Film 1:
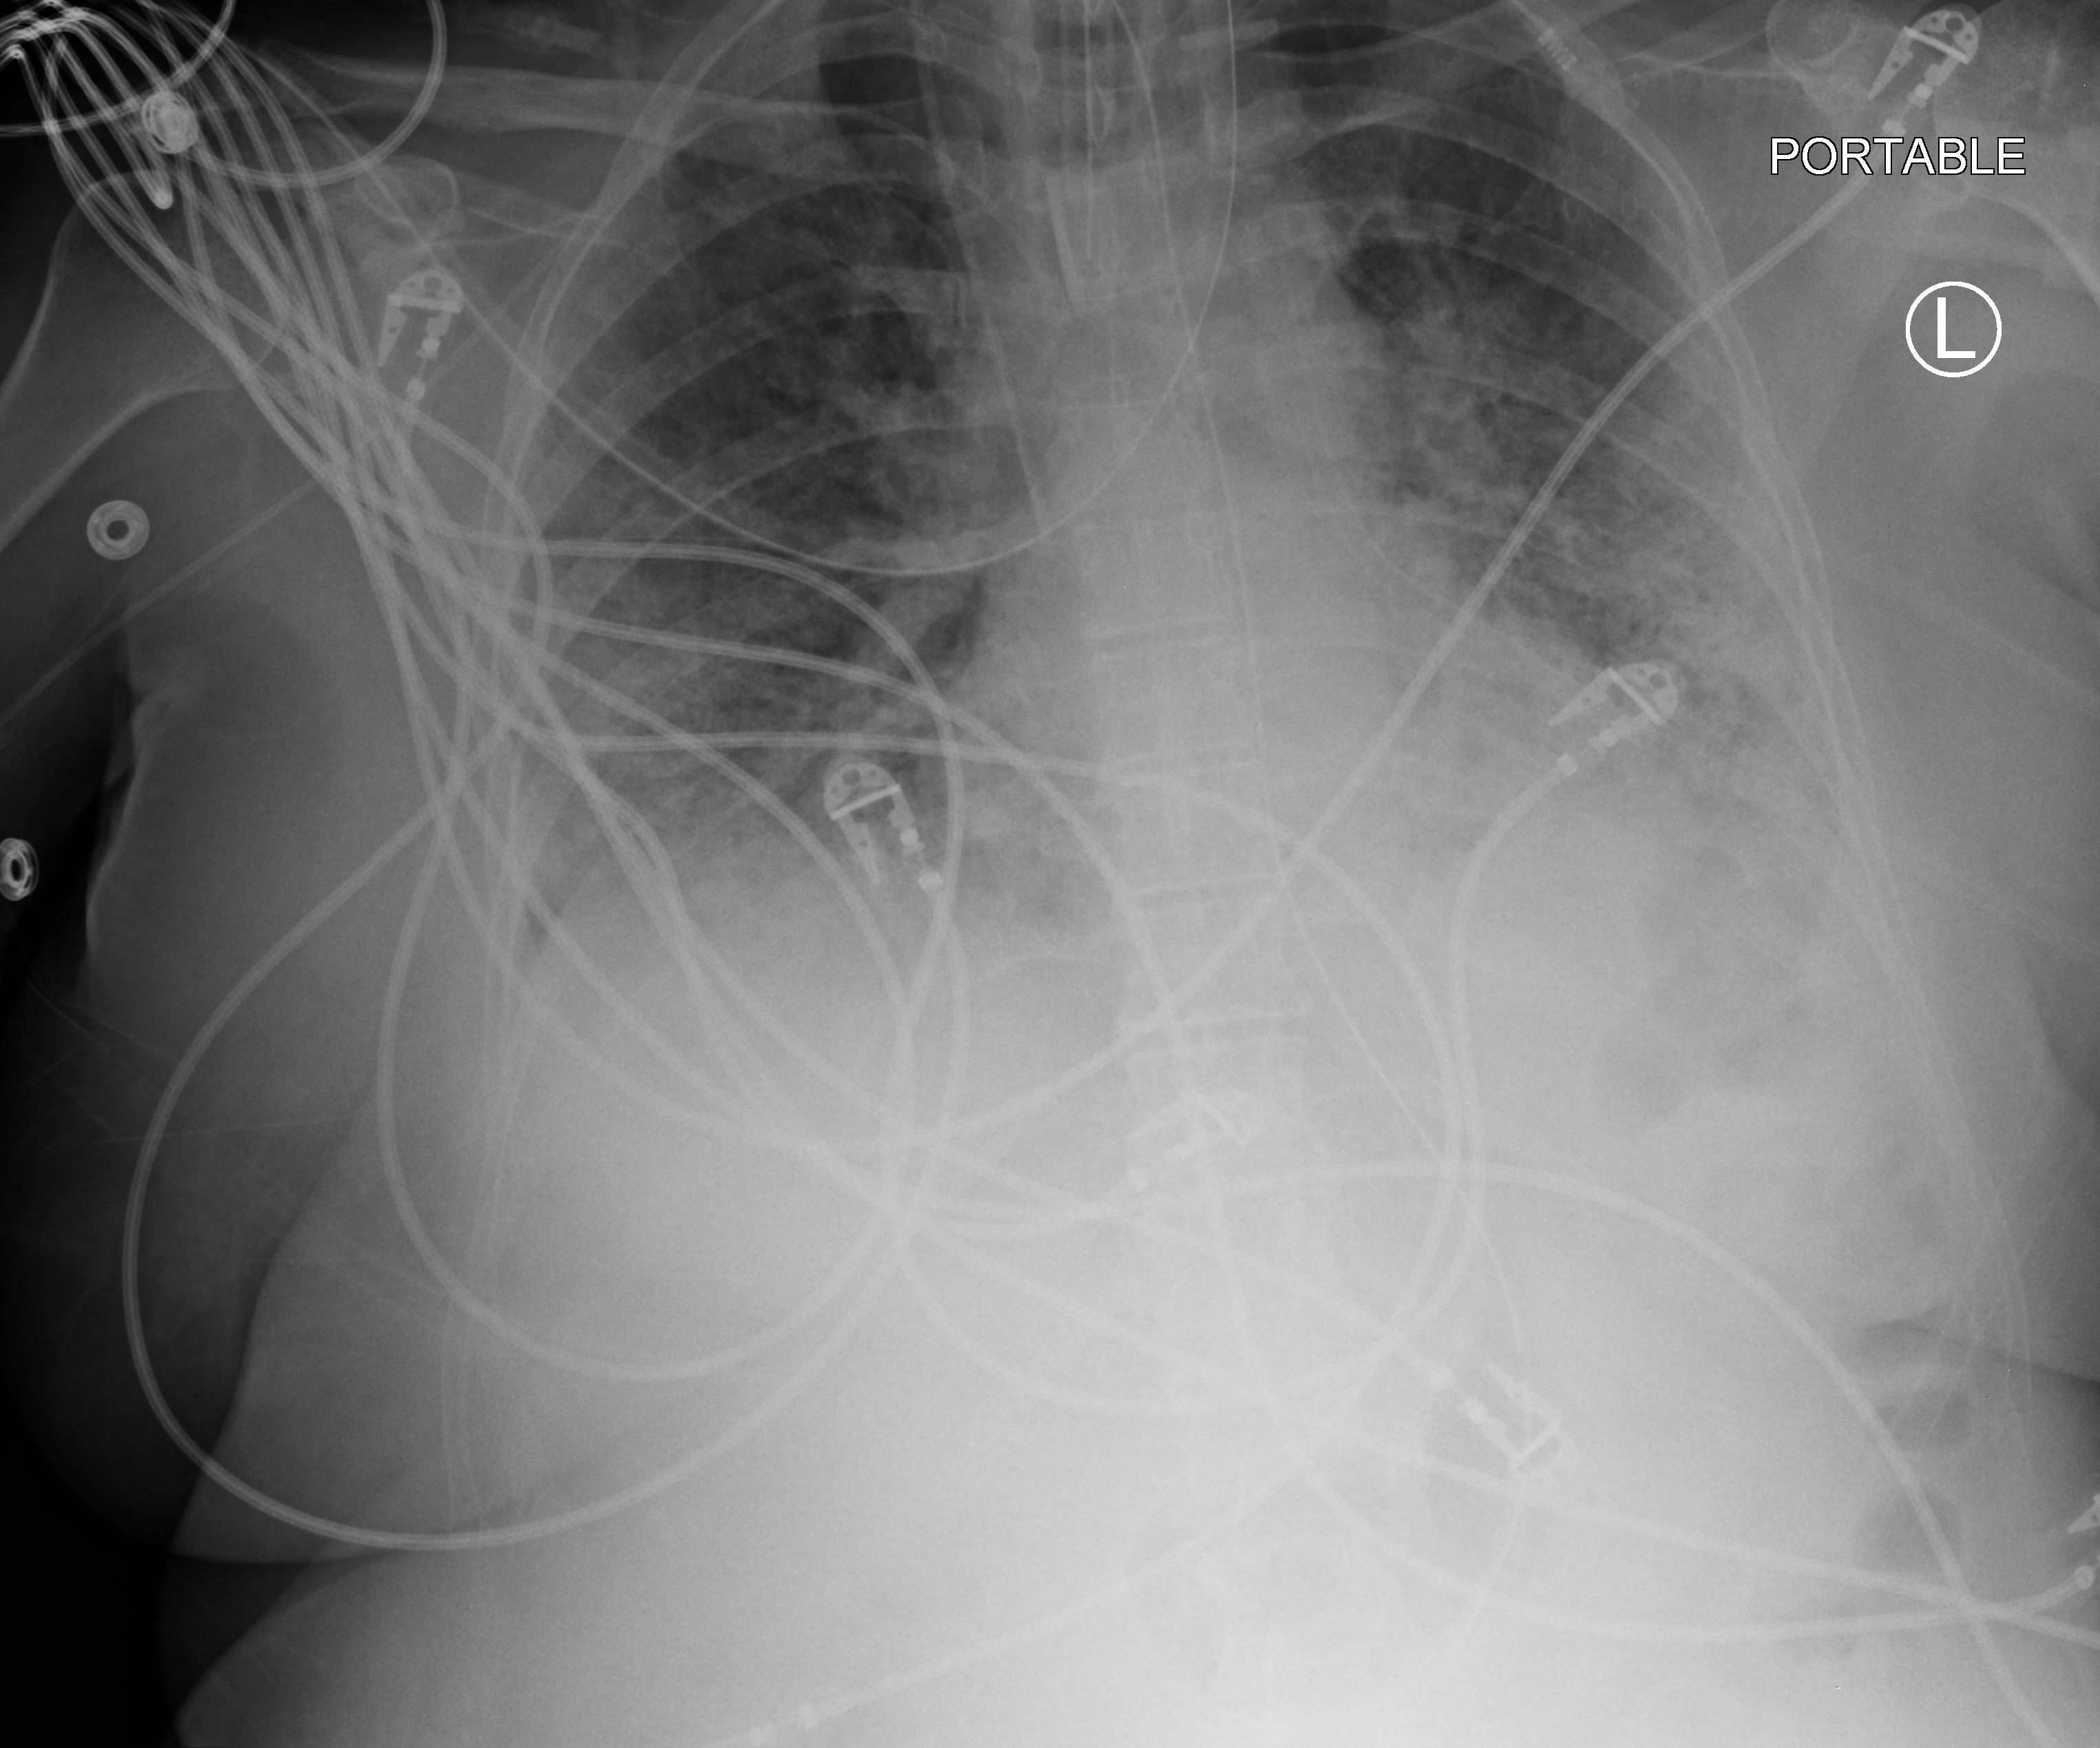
Chest X-ray, frontal view.
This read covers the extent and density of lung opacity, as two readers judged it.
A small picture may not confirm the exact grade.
Right lung: one reader saw ground-glass opacity, involving 51–75%; the other saw mixed opacity, mostly ground-glass, involving over 75%. Left lung: one reader saw mixed opacity, mostly ground-glass, involving 25–50%; the other saw mixed opacity, mostly consolidation, involving 51–75%.
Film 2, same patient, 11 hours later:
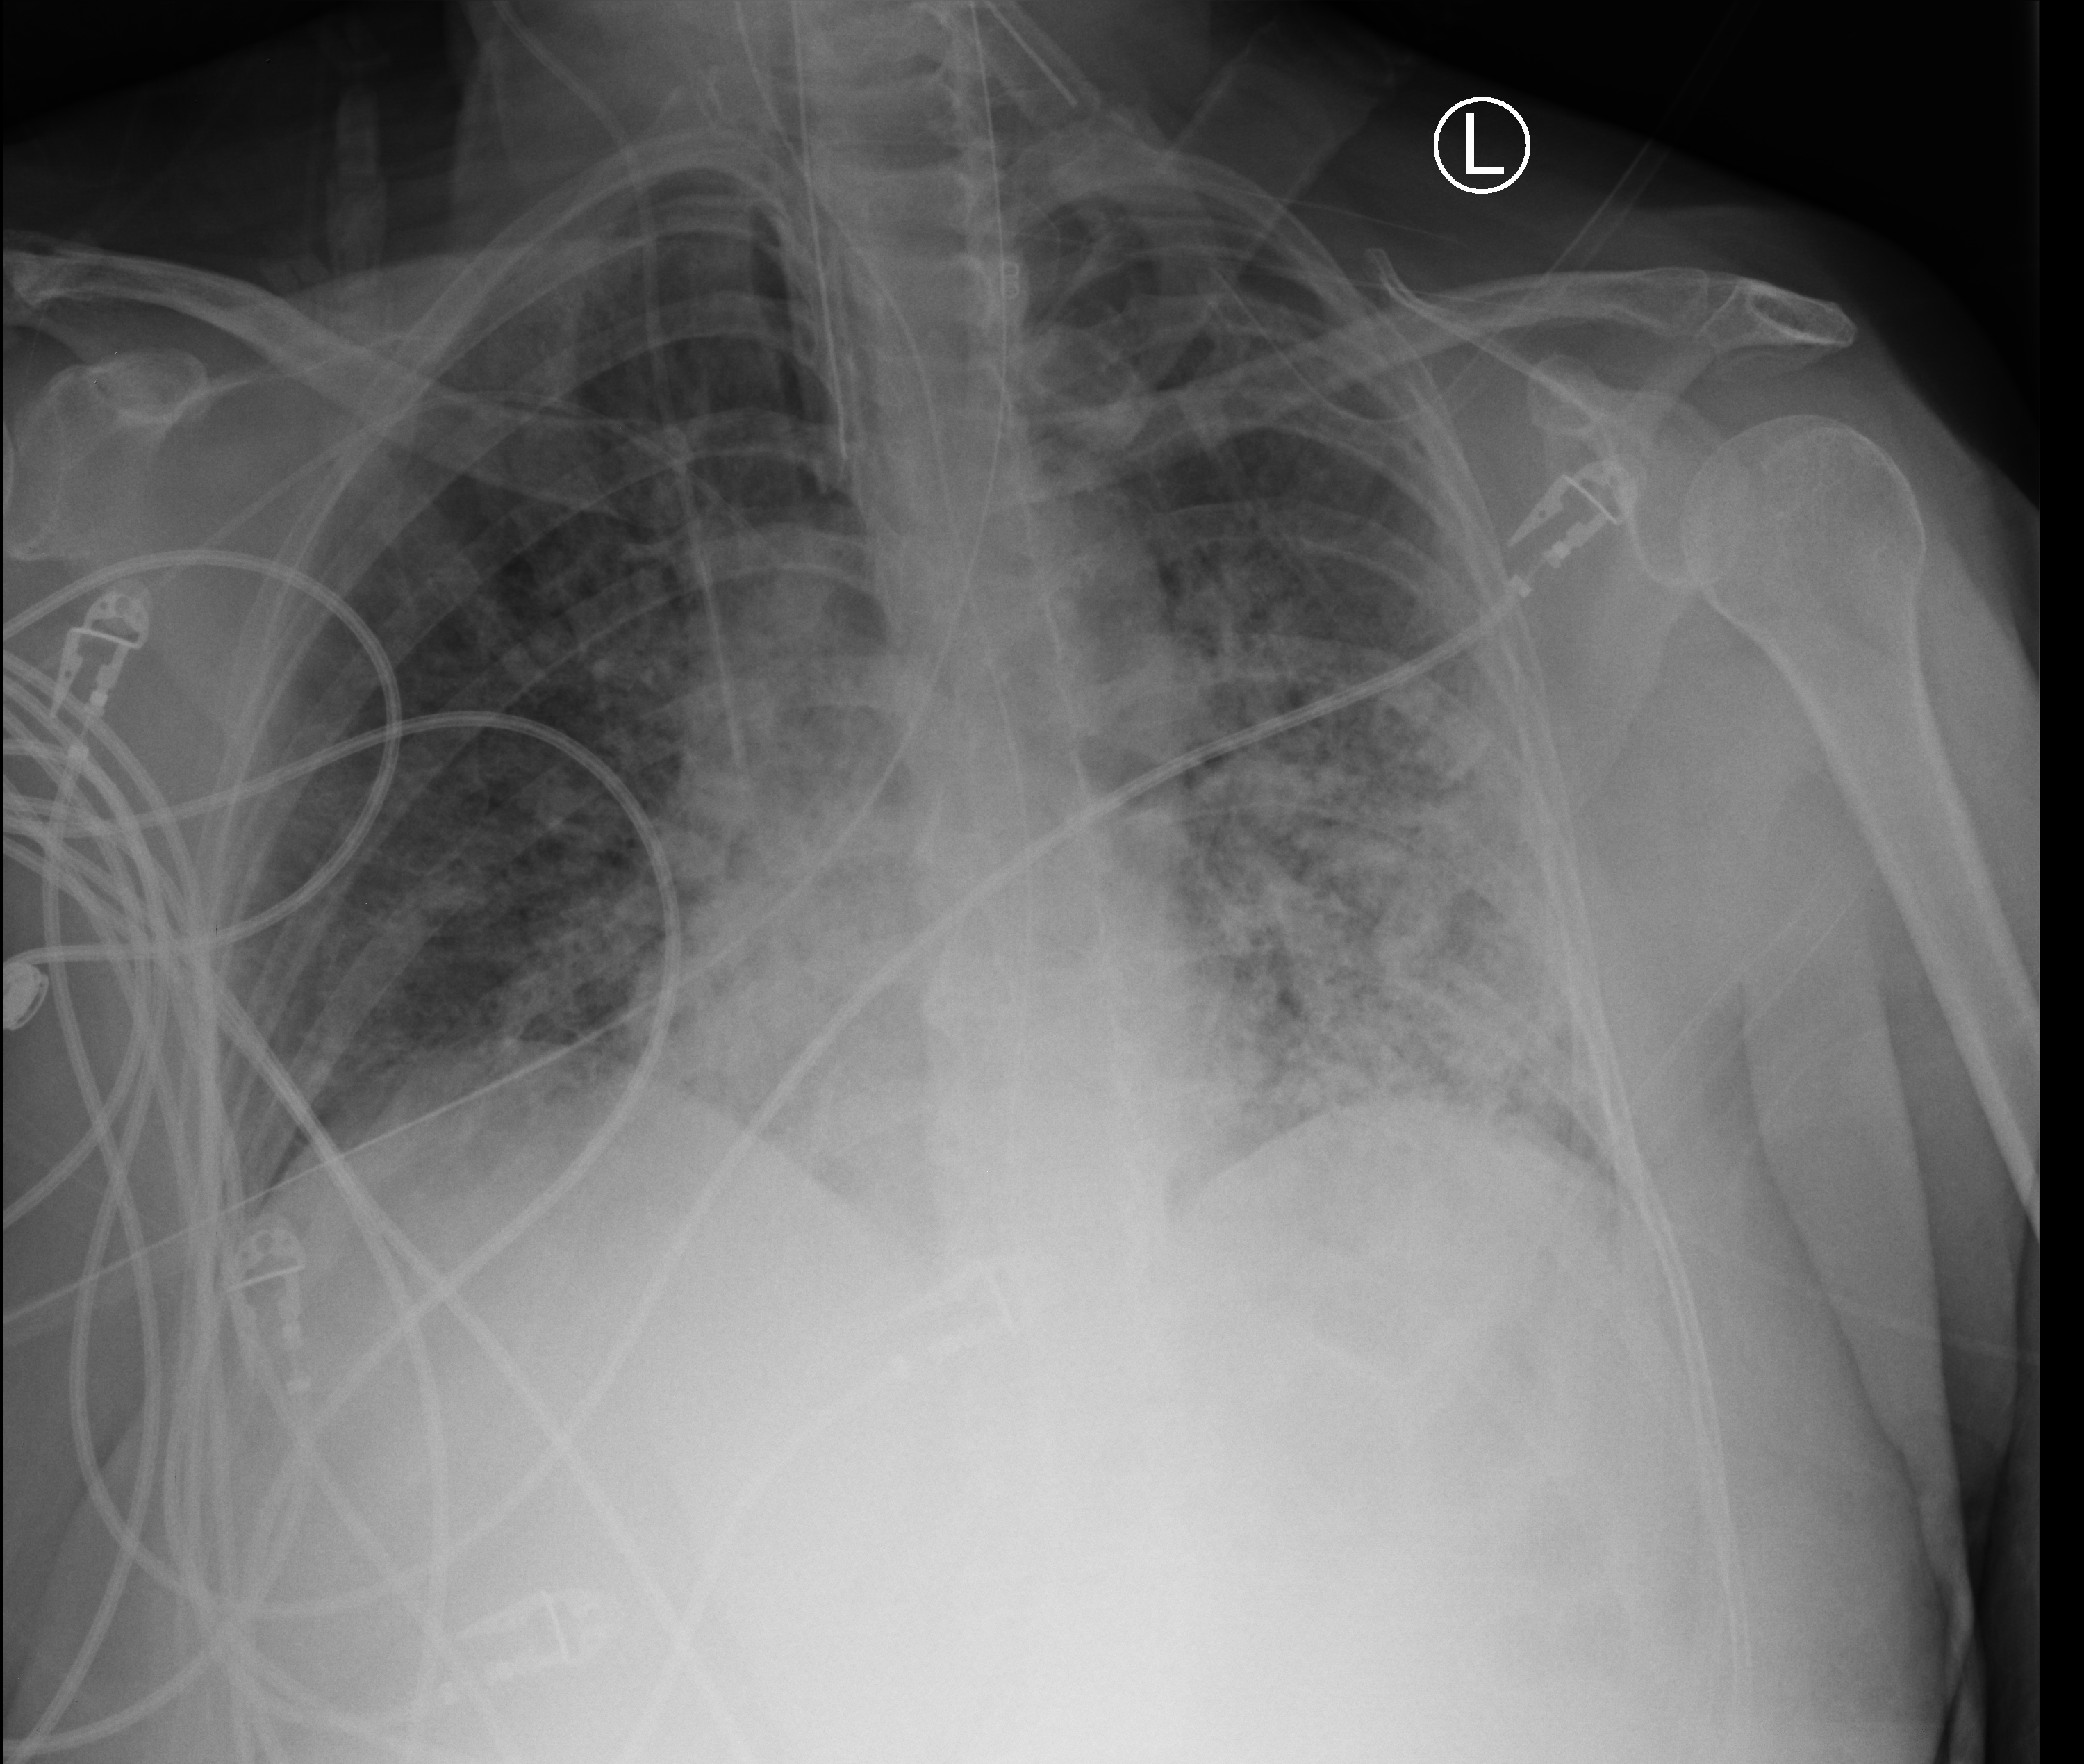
Right lung: one reader saw ground-glass opacity, involving 25–50%; the other saw mixed opacity, mostly ground-glass, involving 51–75%. Left lung: one reader saw mixed opacity, mostly ground-glass, involving 51–75%; the other saw mixed opacity, mostly consolidation, involving 51–75%.
Mean total extent fell from 6 of 8 on the first film to 5.5 on the last.